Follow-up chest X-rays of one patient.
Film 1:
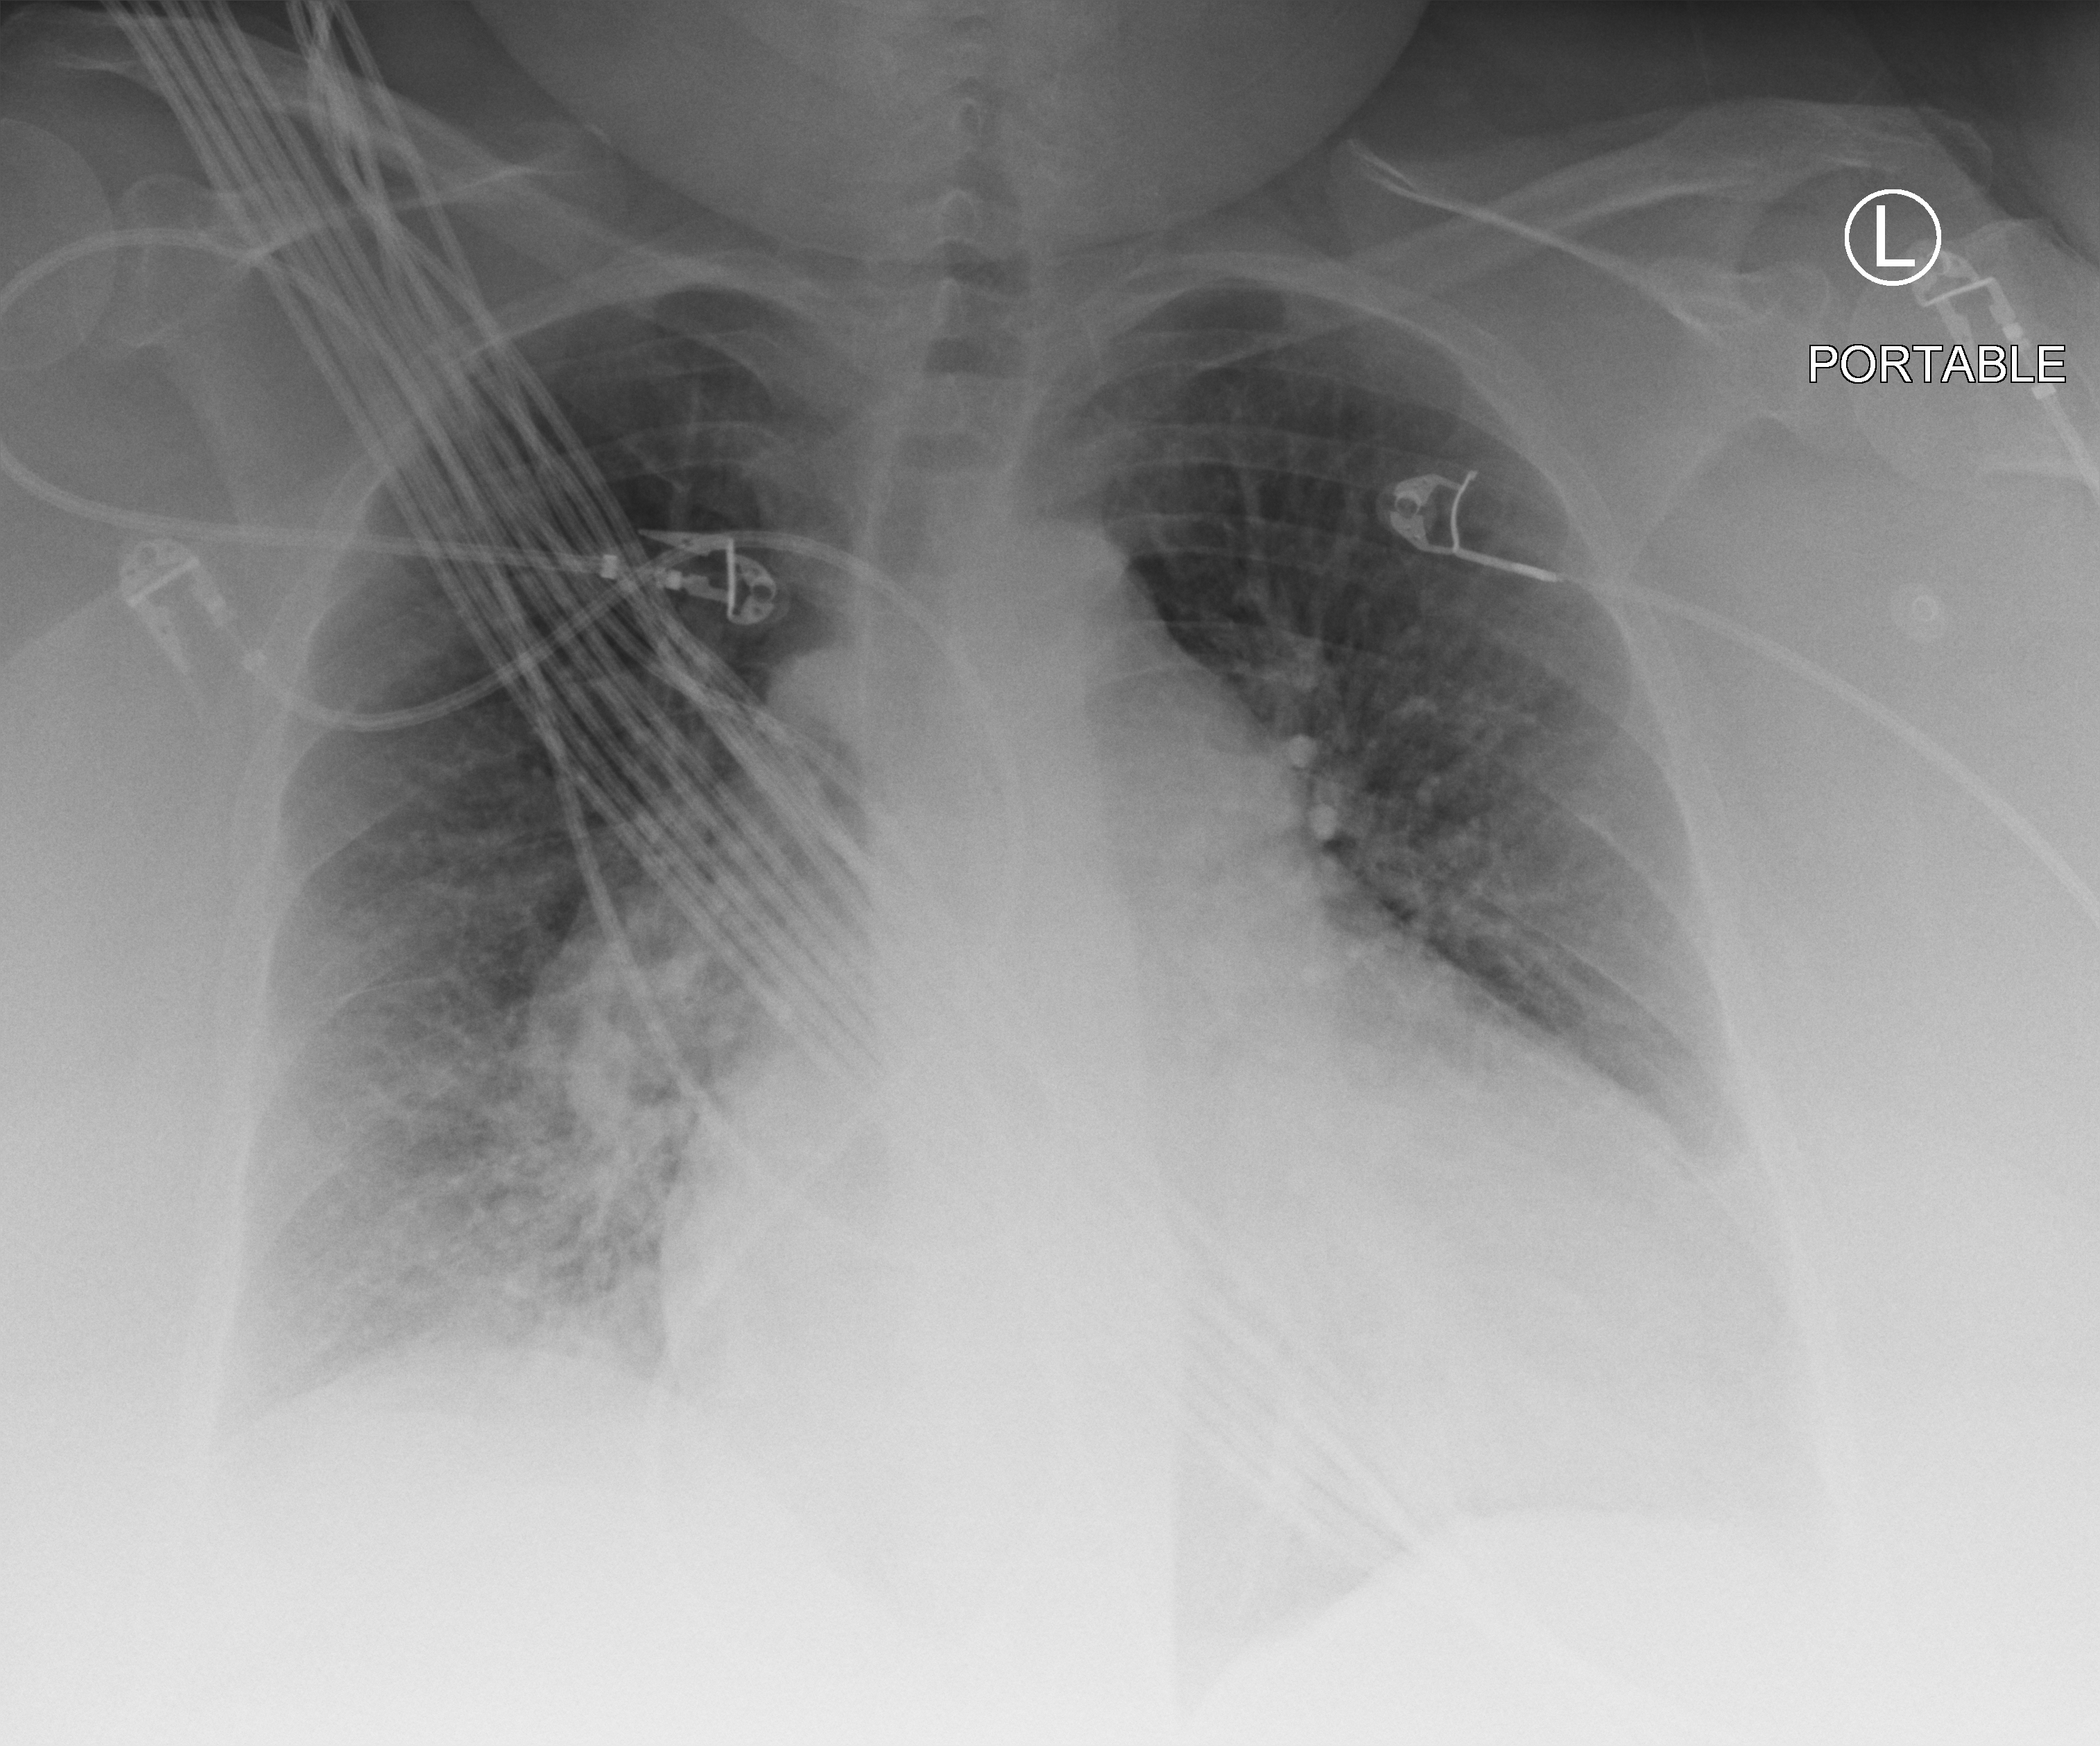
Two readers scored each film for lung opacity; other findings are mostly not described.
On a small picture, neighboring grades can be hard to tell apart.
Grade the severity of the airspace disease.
Right lung: ground-glass opacity, involving up to 50% (readers differ). Left lung: clear.
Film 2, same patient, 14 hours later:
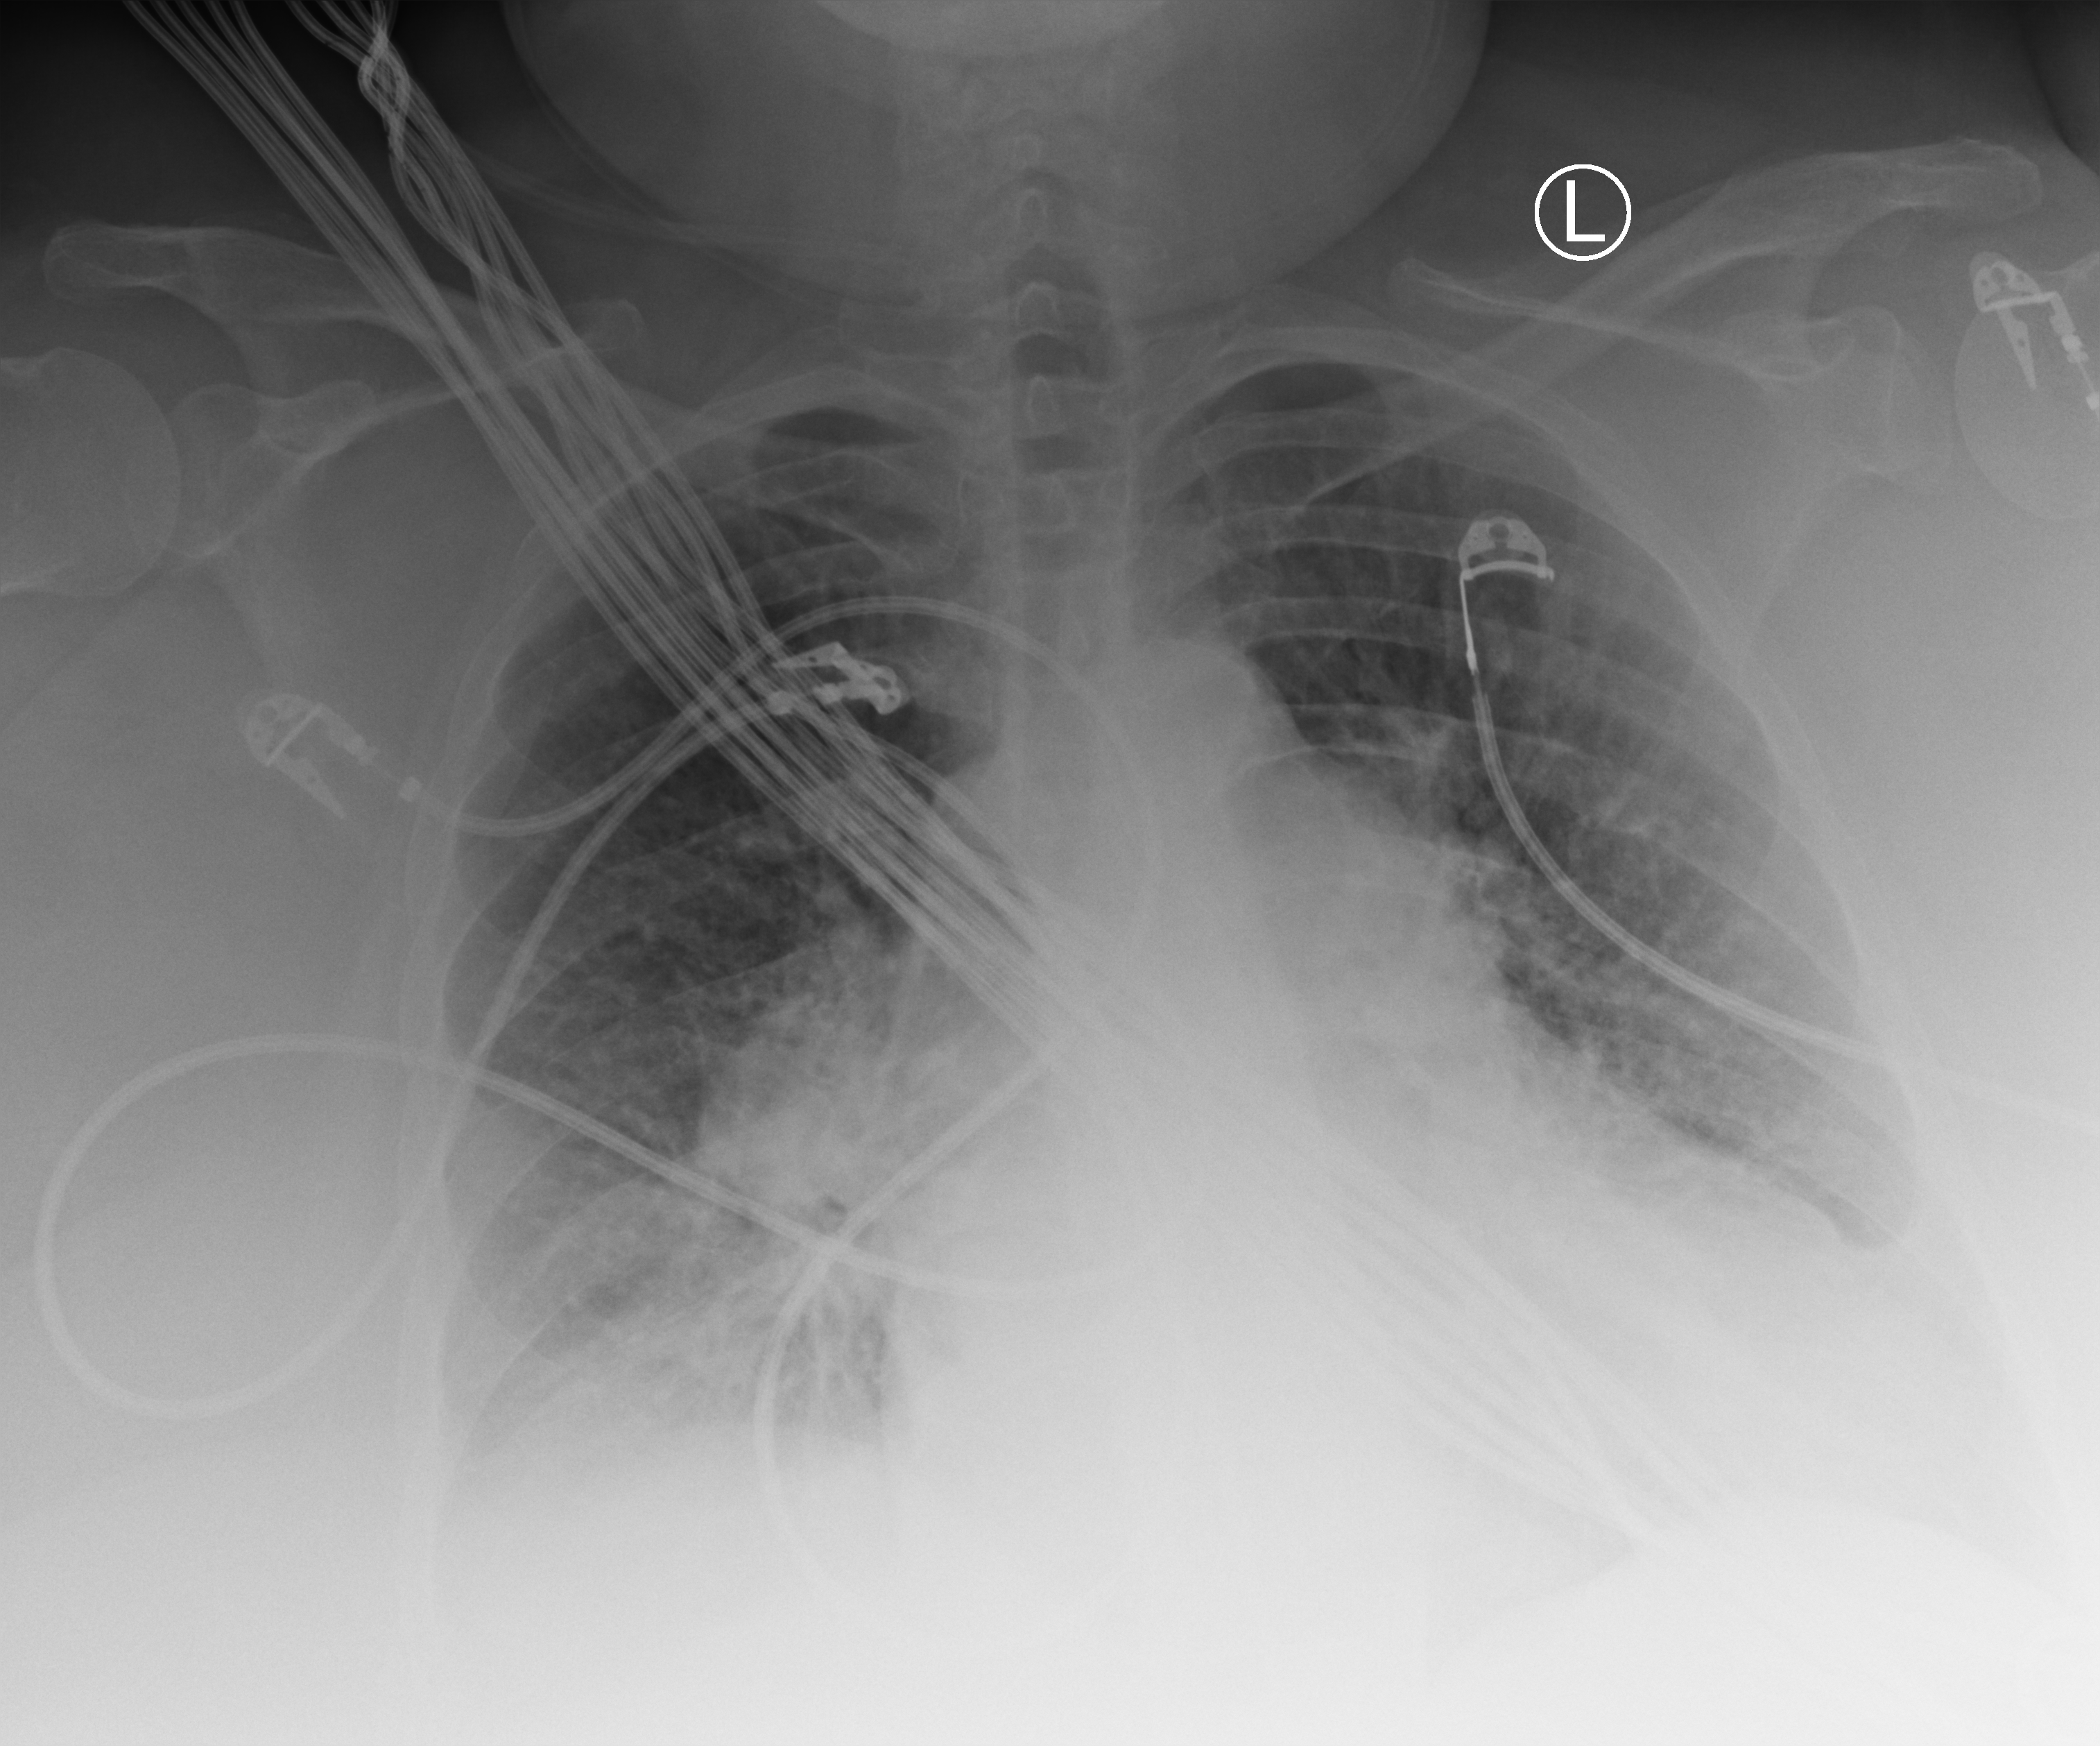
Right lung: one reader saw mixed opacity, mostly consolidation, involving 25–50%; the other saw ground-glass opacity, involving under 25%. Left lung: clear.
Mean total extent is 1.5 of 8 on both the first and the last film.